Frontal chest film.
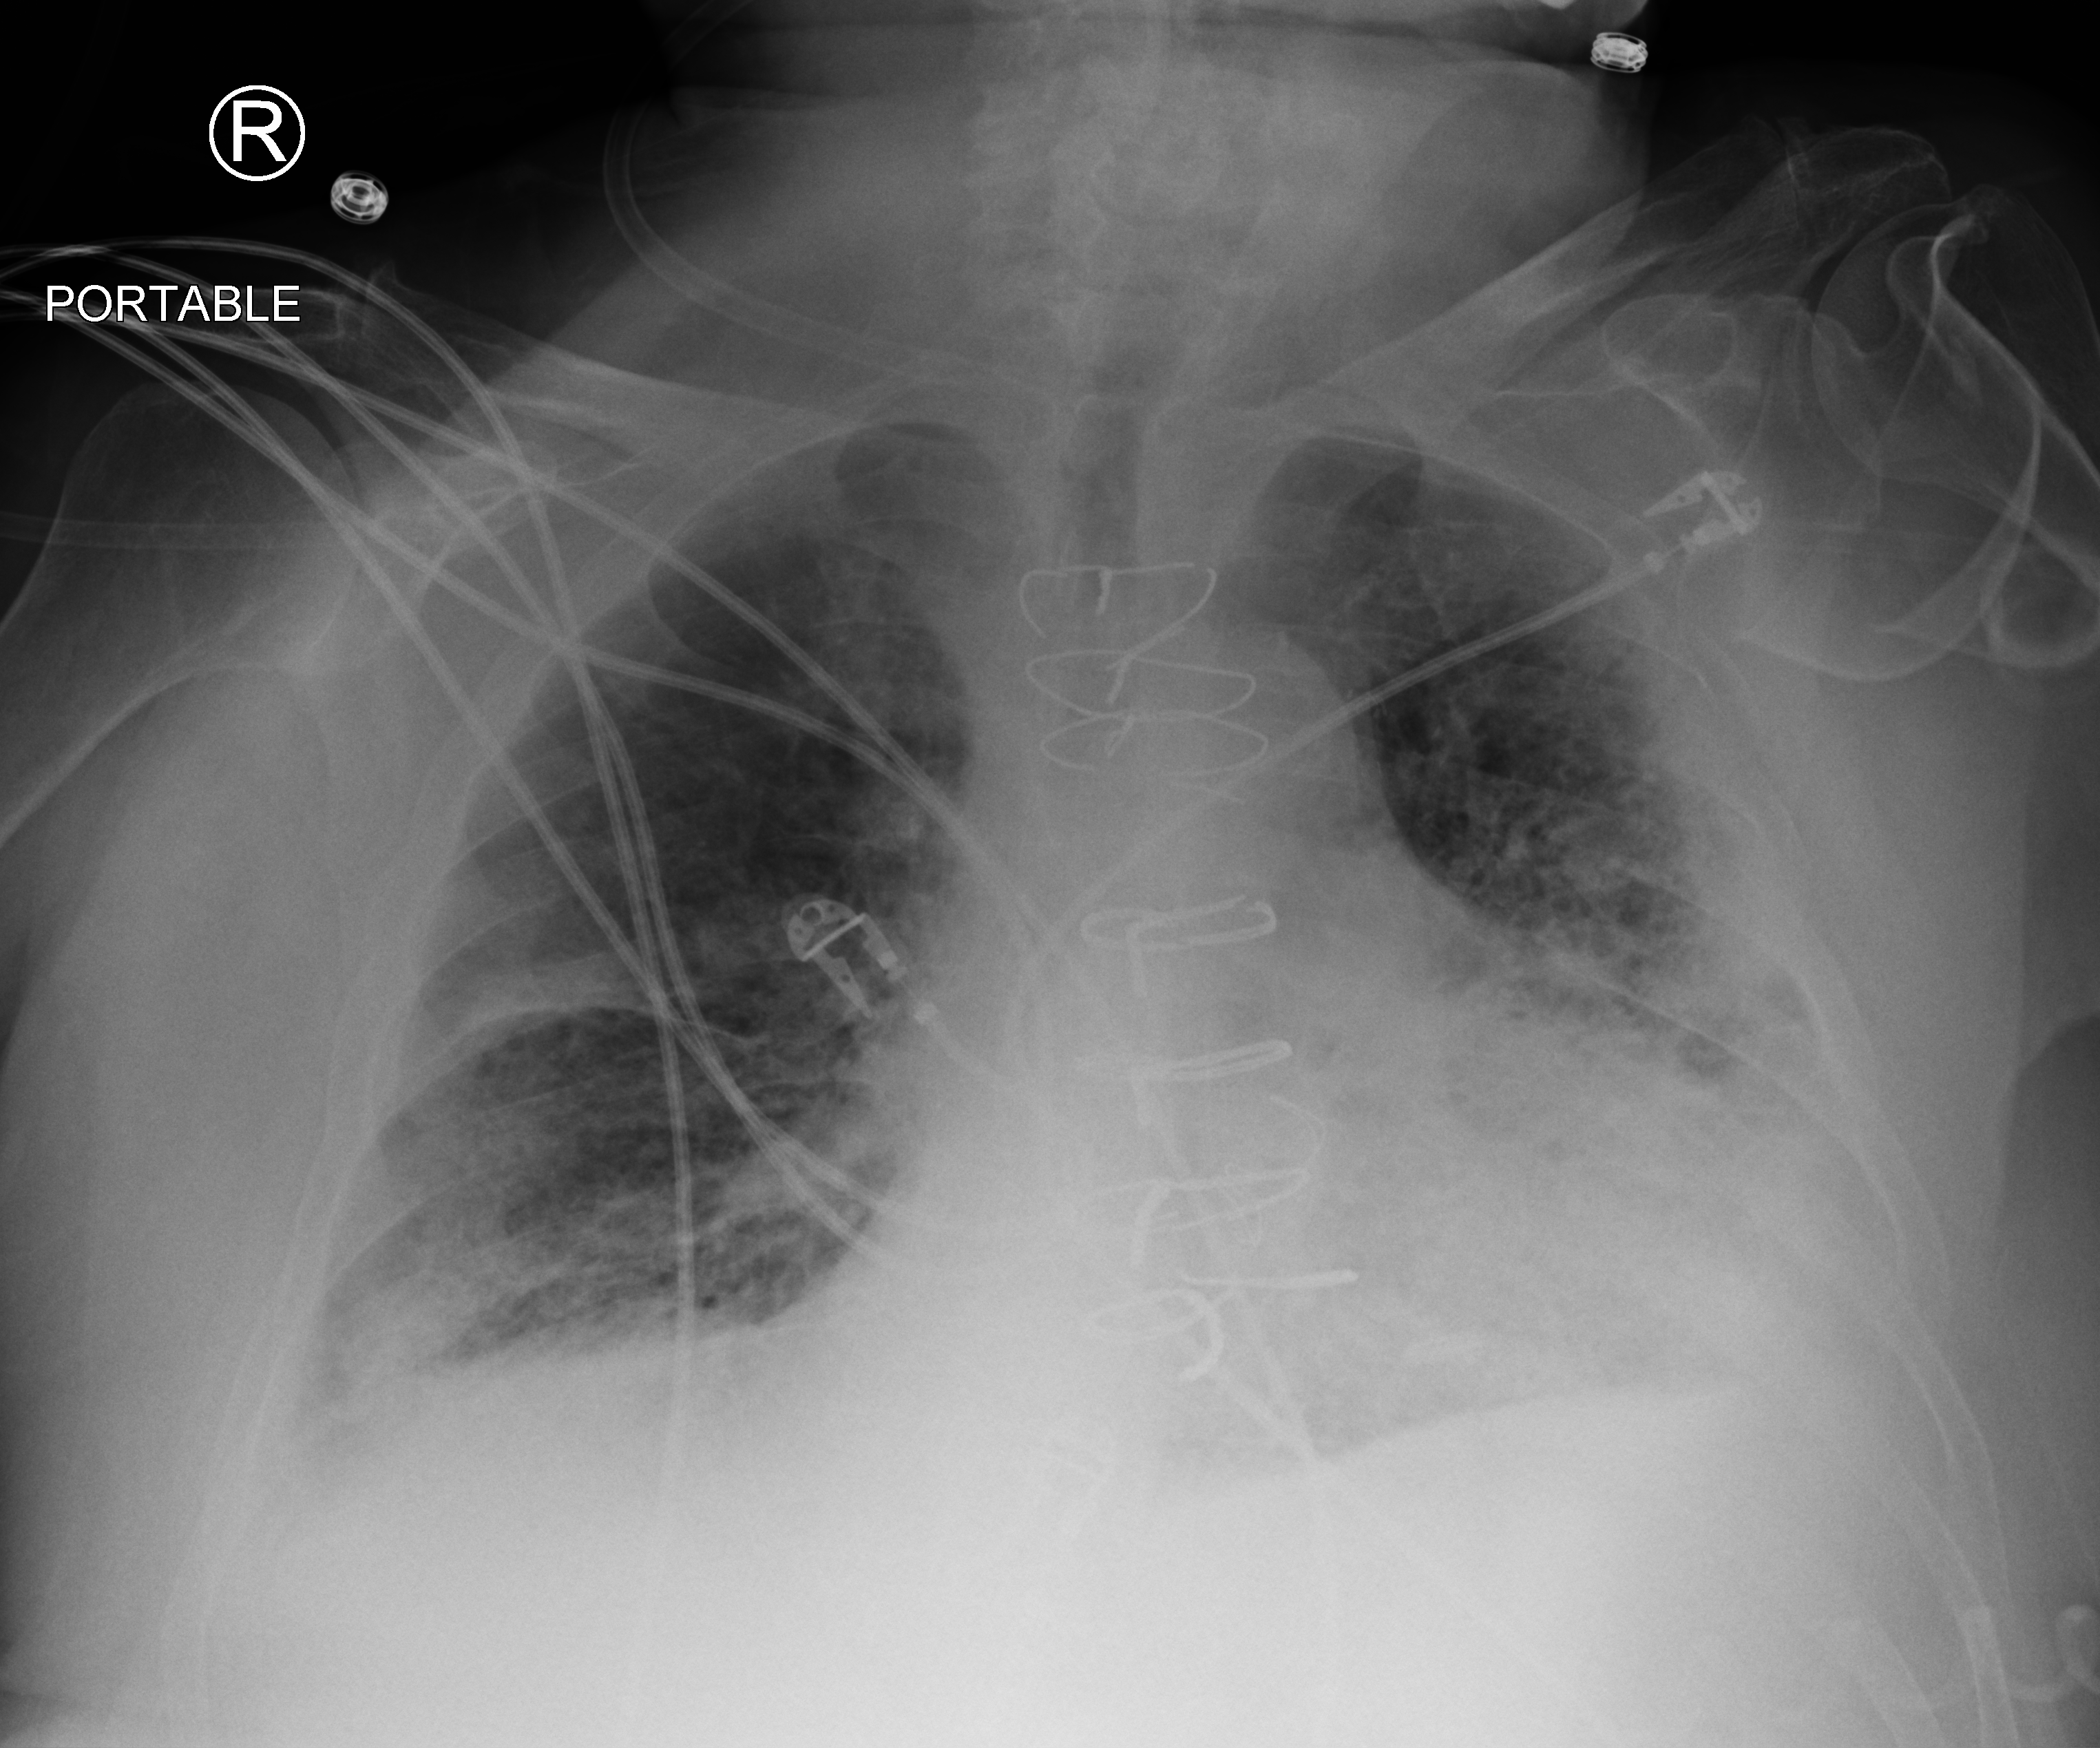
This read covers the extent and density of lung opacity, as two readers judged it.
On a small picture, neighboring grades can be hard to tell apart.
Right lung: one reader saw mixed opacity, mostly ground-glass, involving 25–50%; the other saw mixed opacity, mostly consolidation, involving 25–50%. Left lung: mixed opacity, mostly consolidation, involving 51–75%.